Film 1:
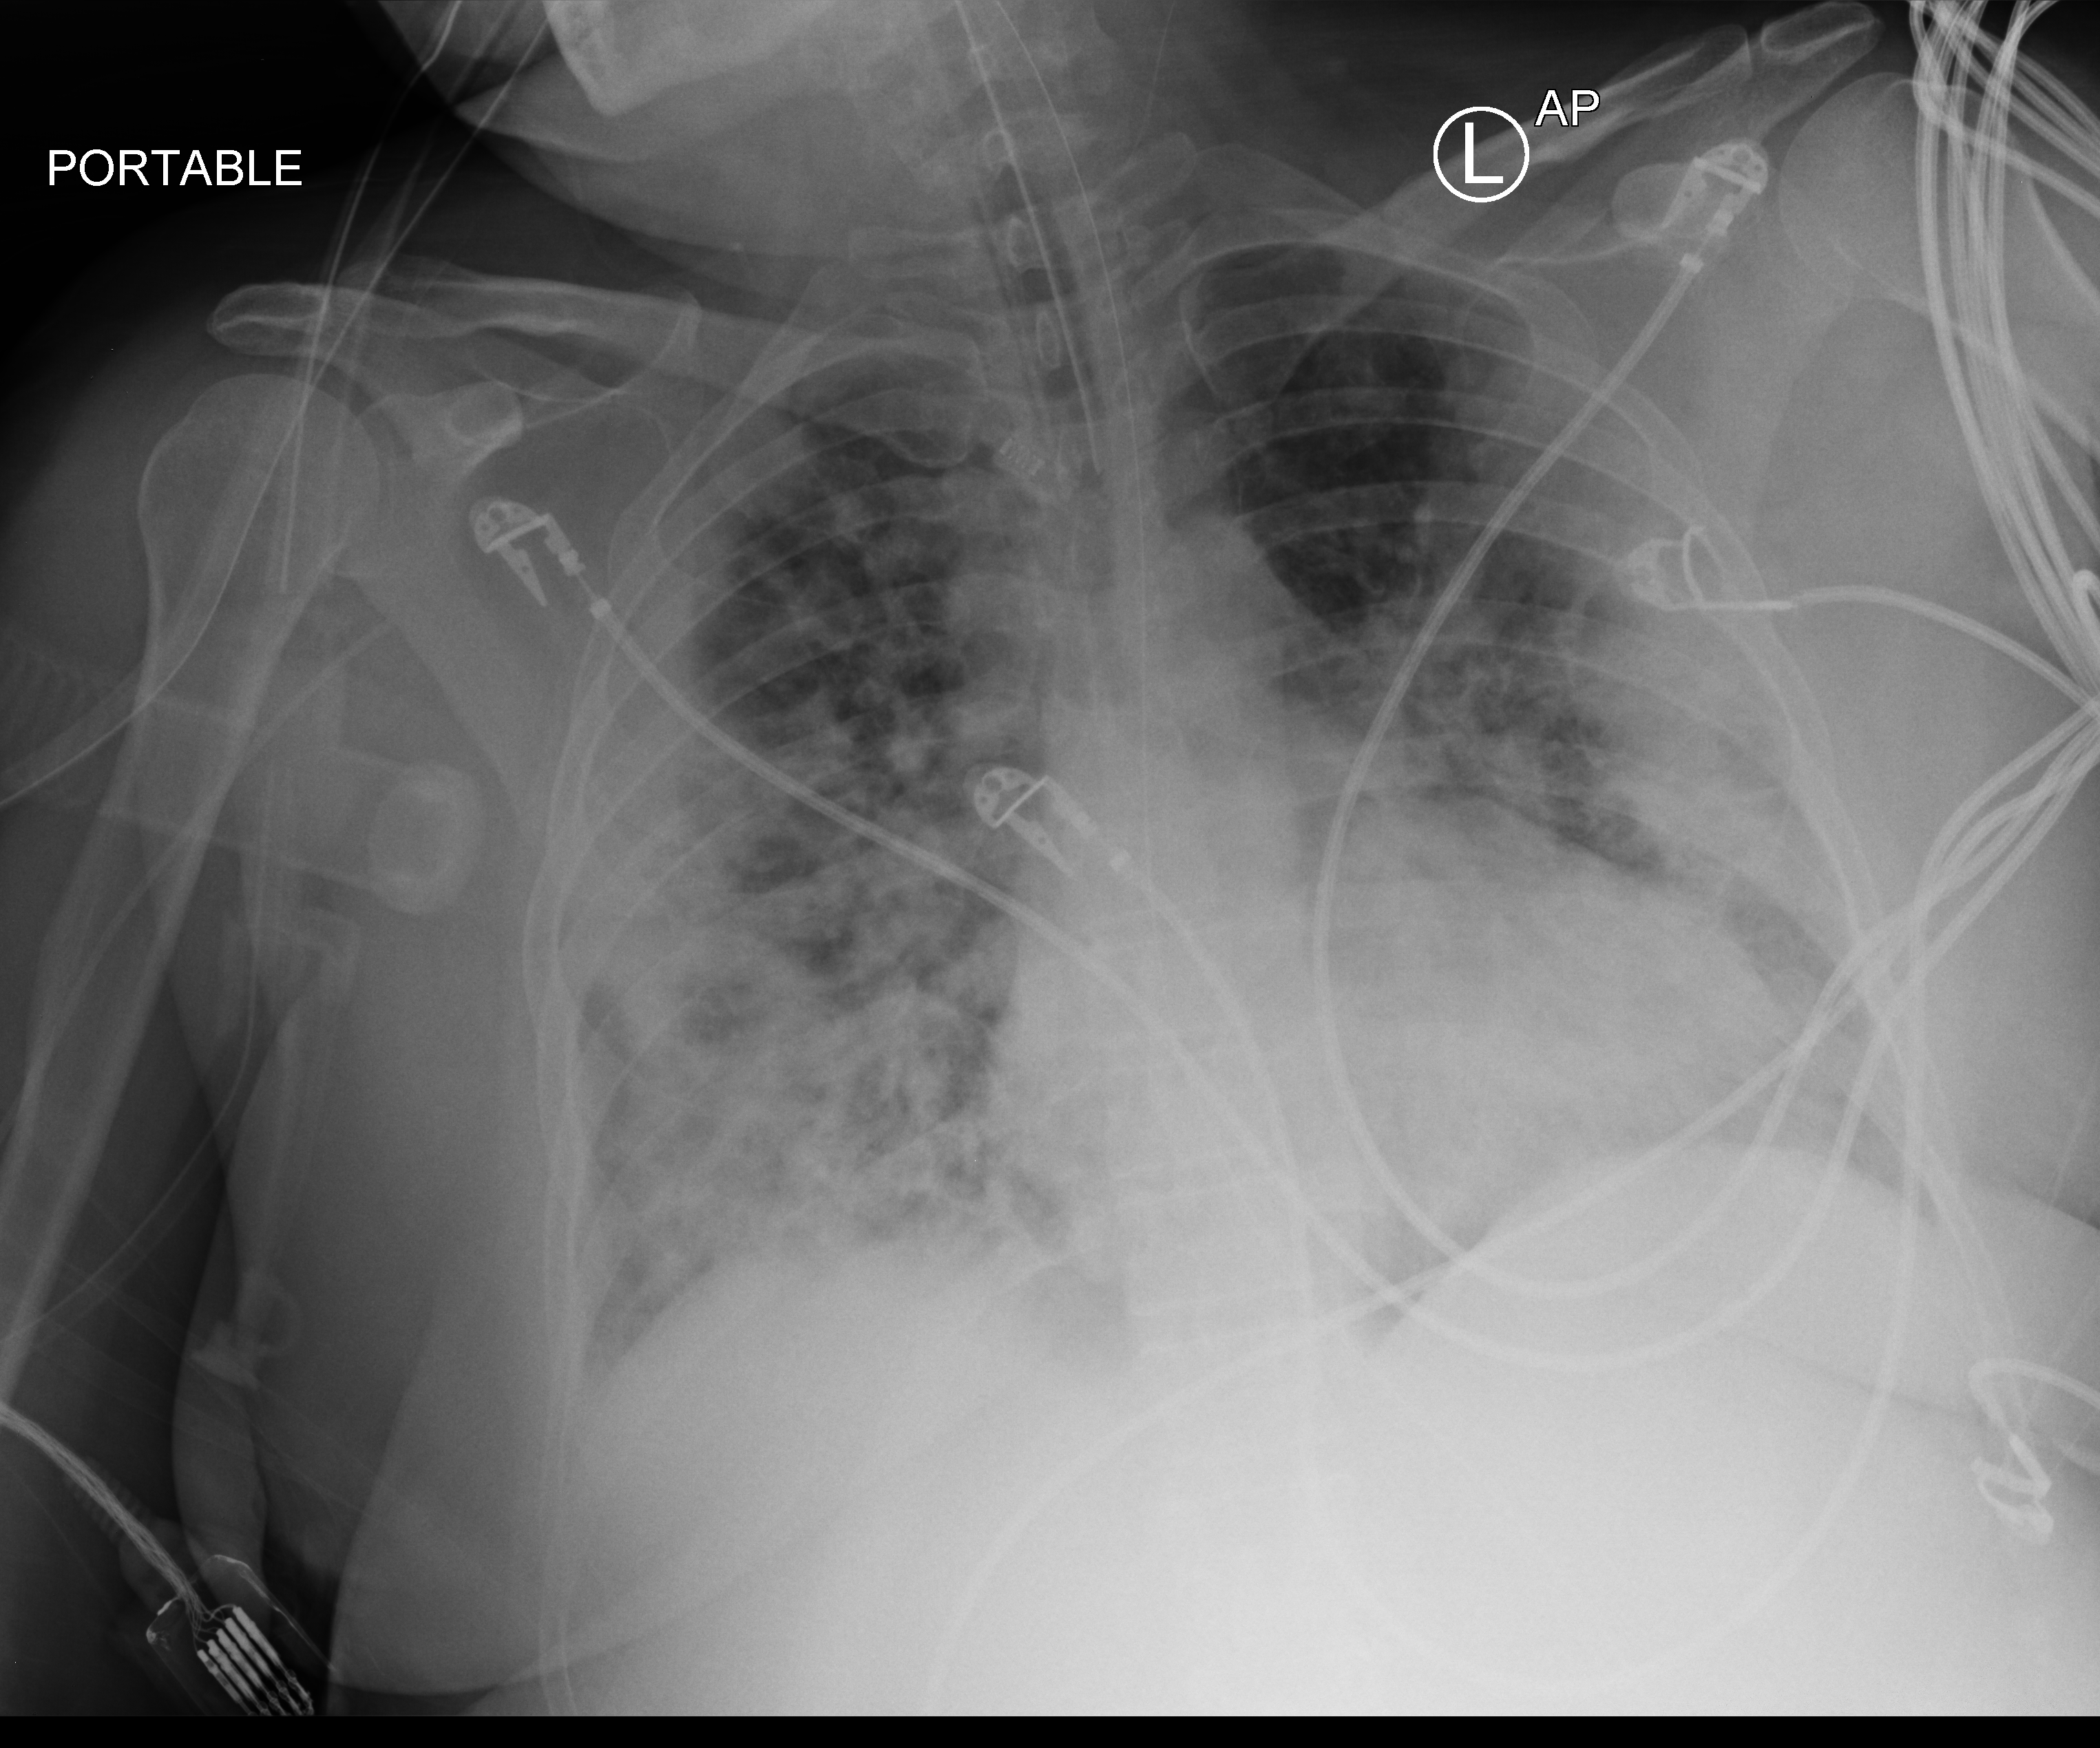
Frontal chest film.
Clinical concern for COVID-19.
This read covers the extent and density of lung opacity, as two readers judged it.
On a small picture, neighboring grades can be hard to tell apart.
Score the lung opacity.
Right lung: mixed opacity, mostly consolidation, involving over 75%. Left lung: mixed opacity, mostly consolidation, involving over 75%.
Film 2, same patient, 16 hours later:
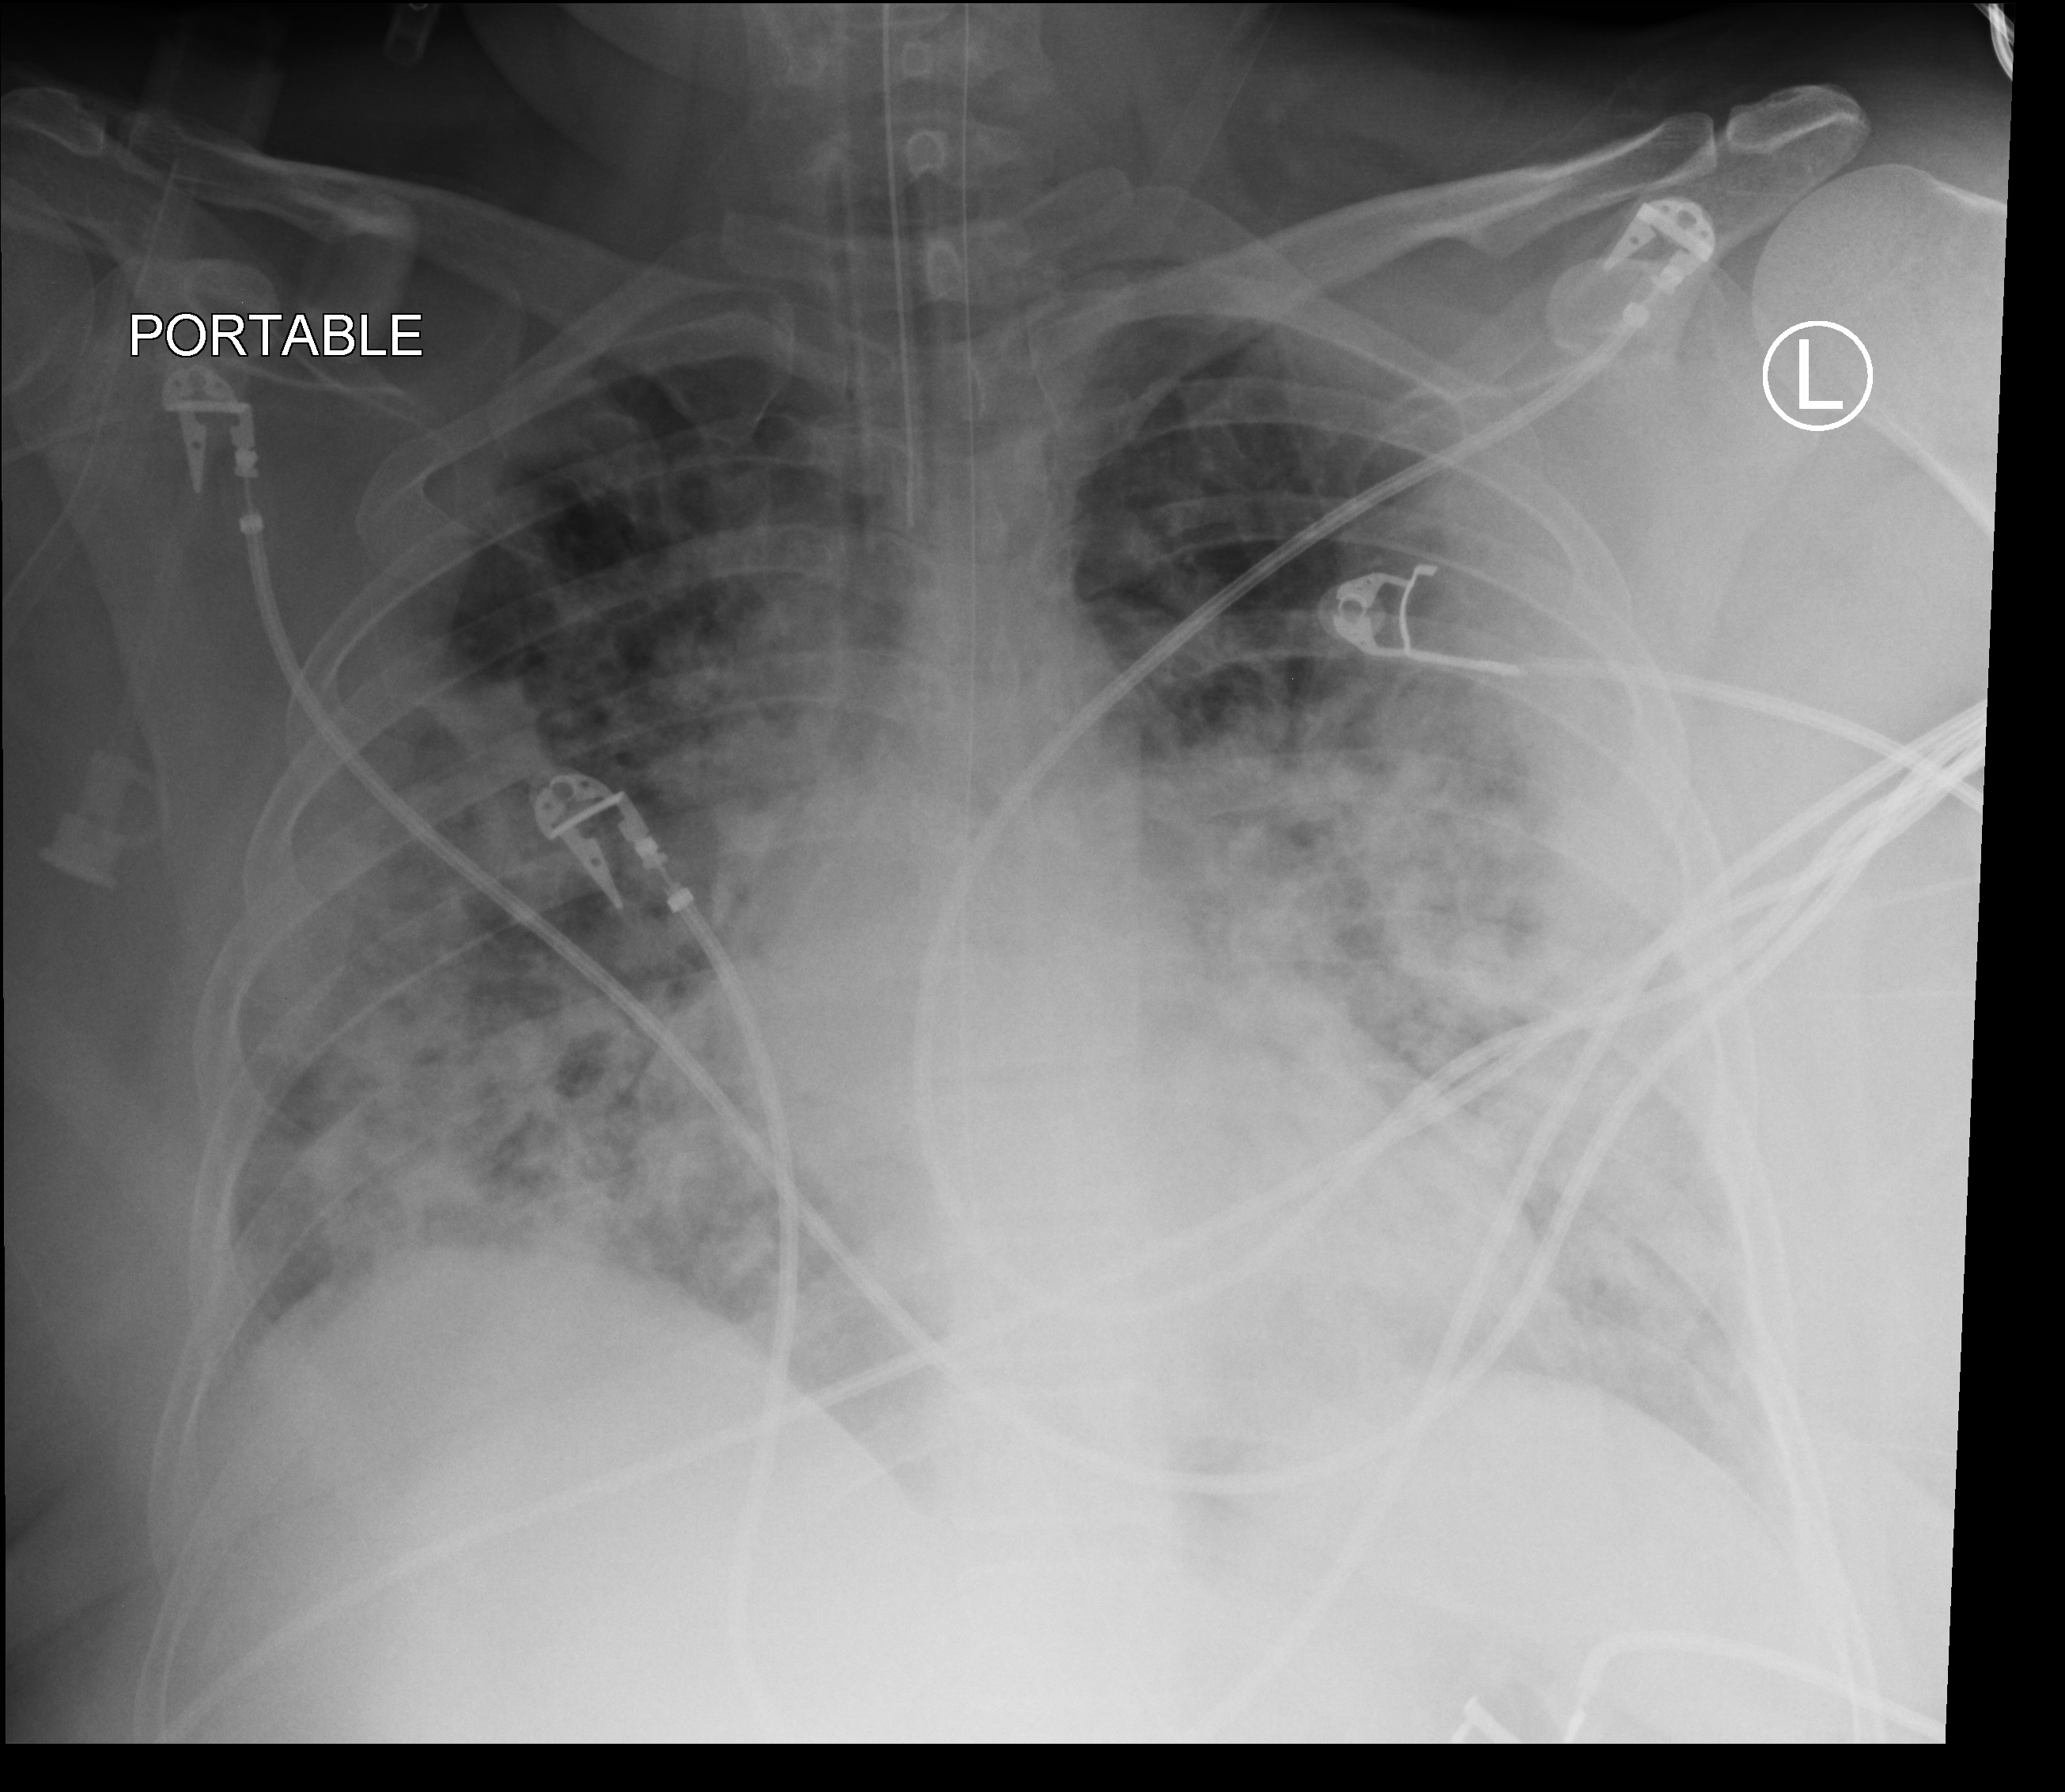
Right lung: mixed opacity, mostly consolidation, involving over 75%. Left lung: mixed opacity, mostly consolidation, involving over 75%.
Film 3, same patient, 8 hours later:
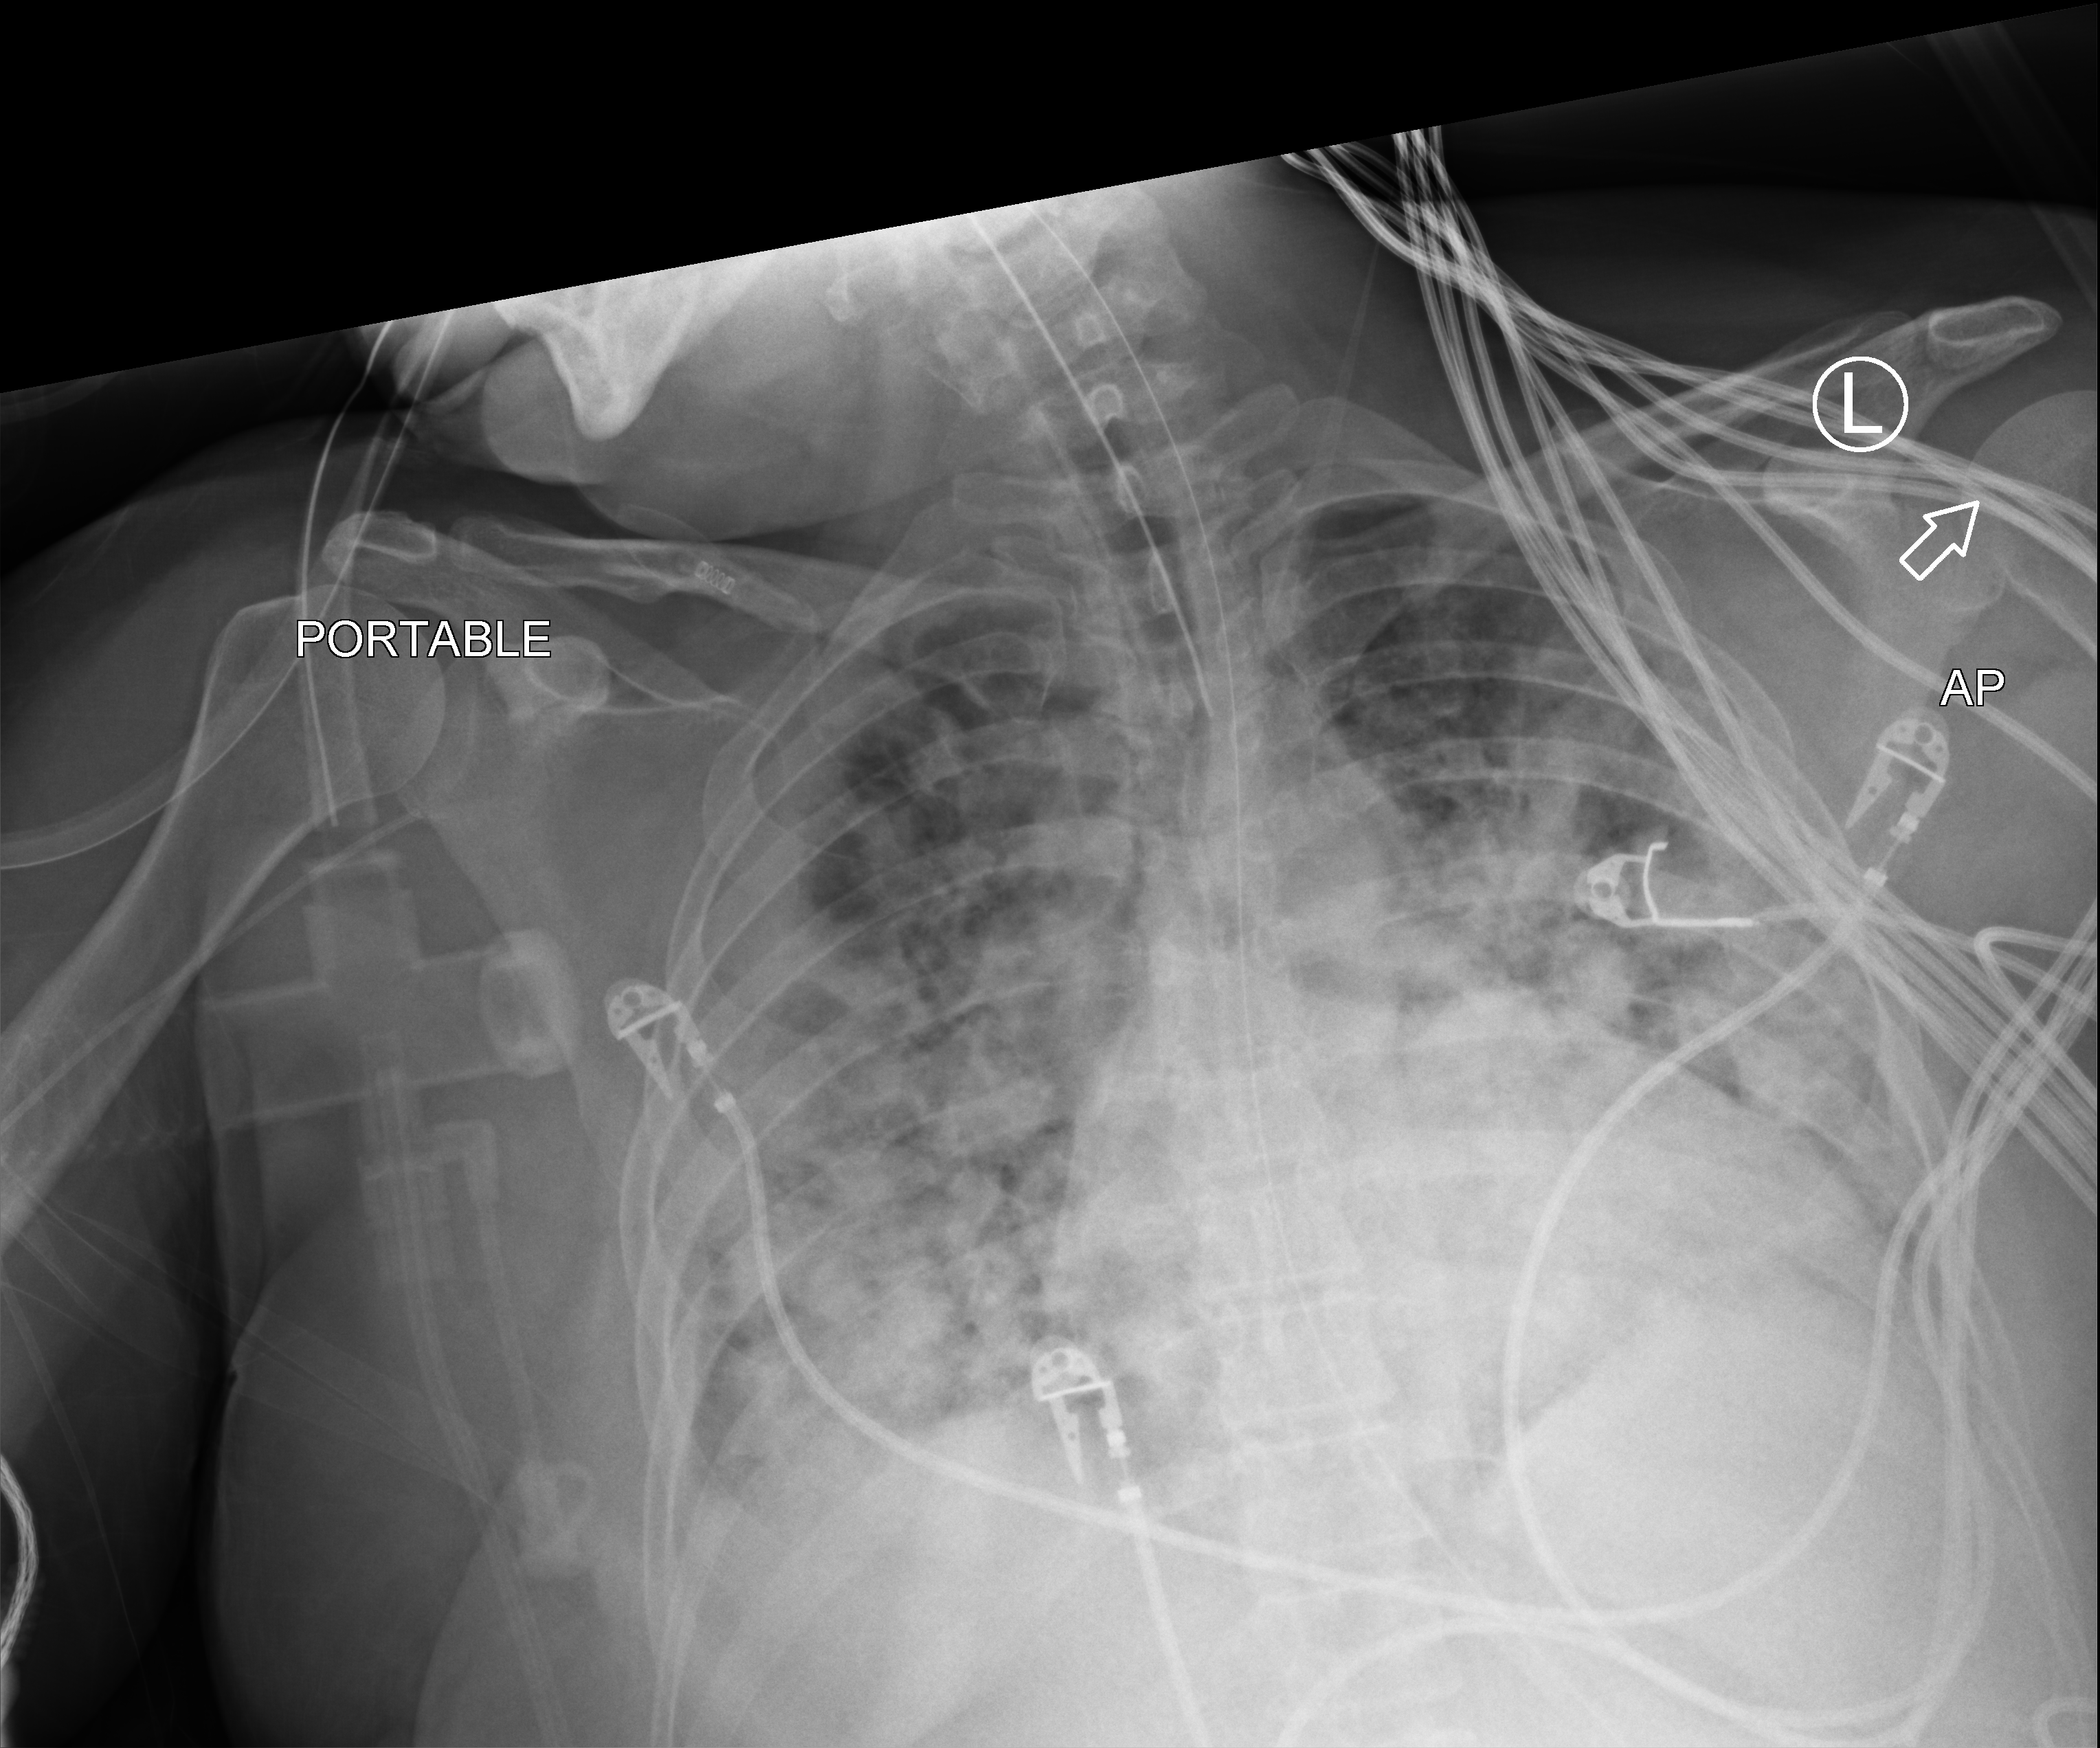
Right lung: mixed opacity, mostly consolidation, involving over 75%. Left lung: mixed opacity, mostly consolidation, involving over 75%.
Mean total extent is 8 of 8 on both the first and the last film.